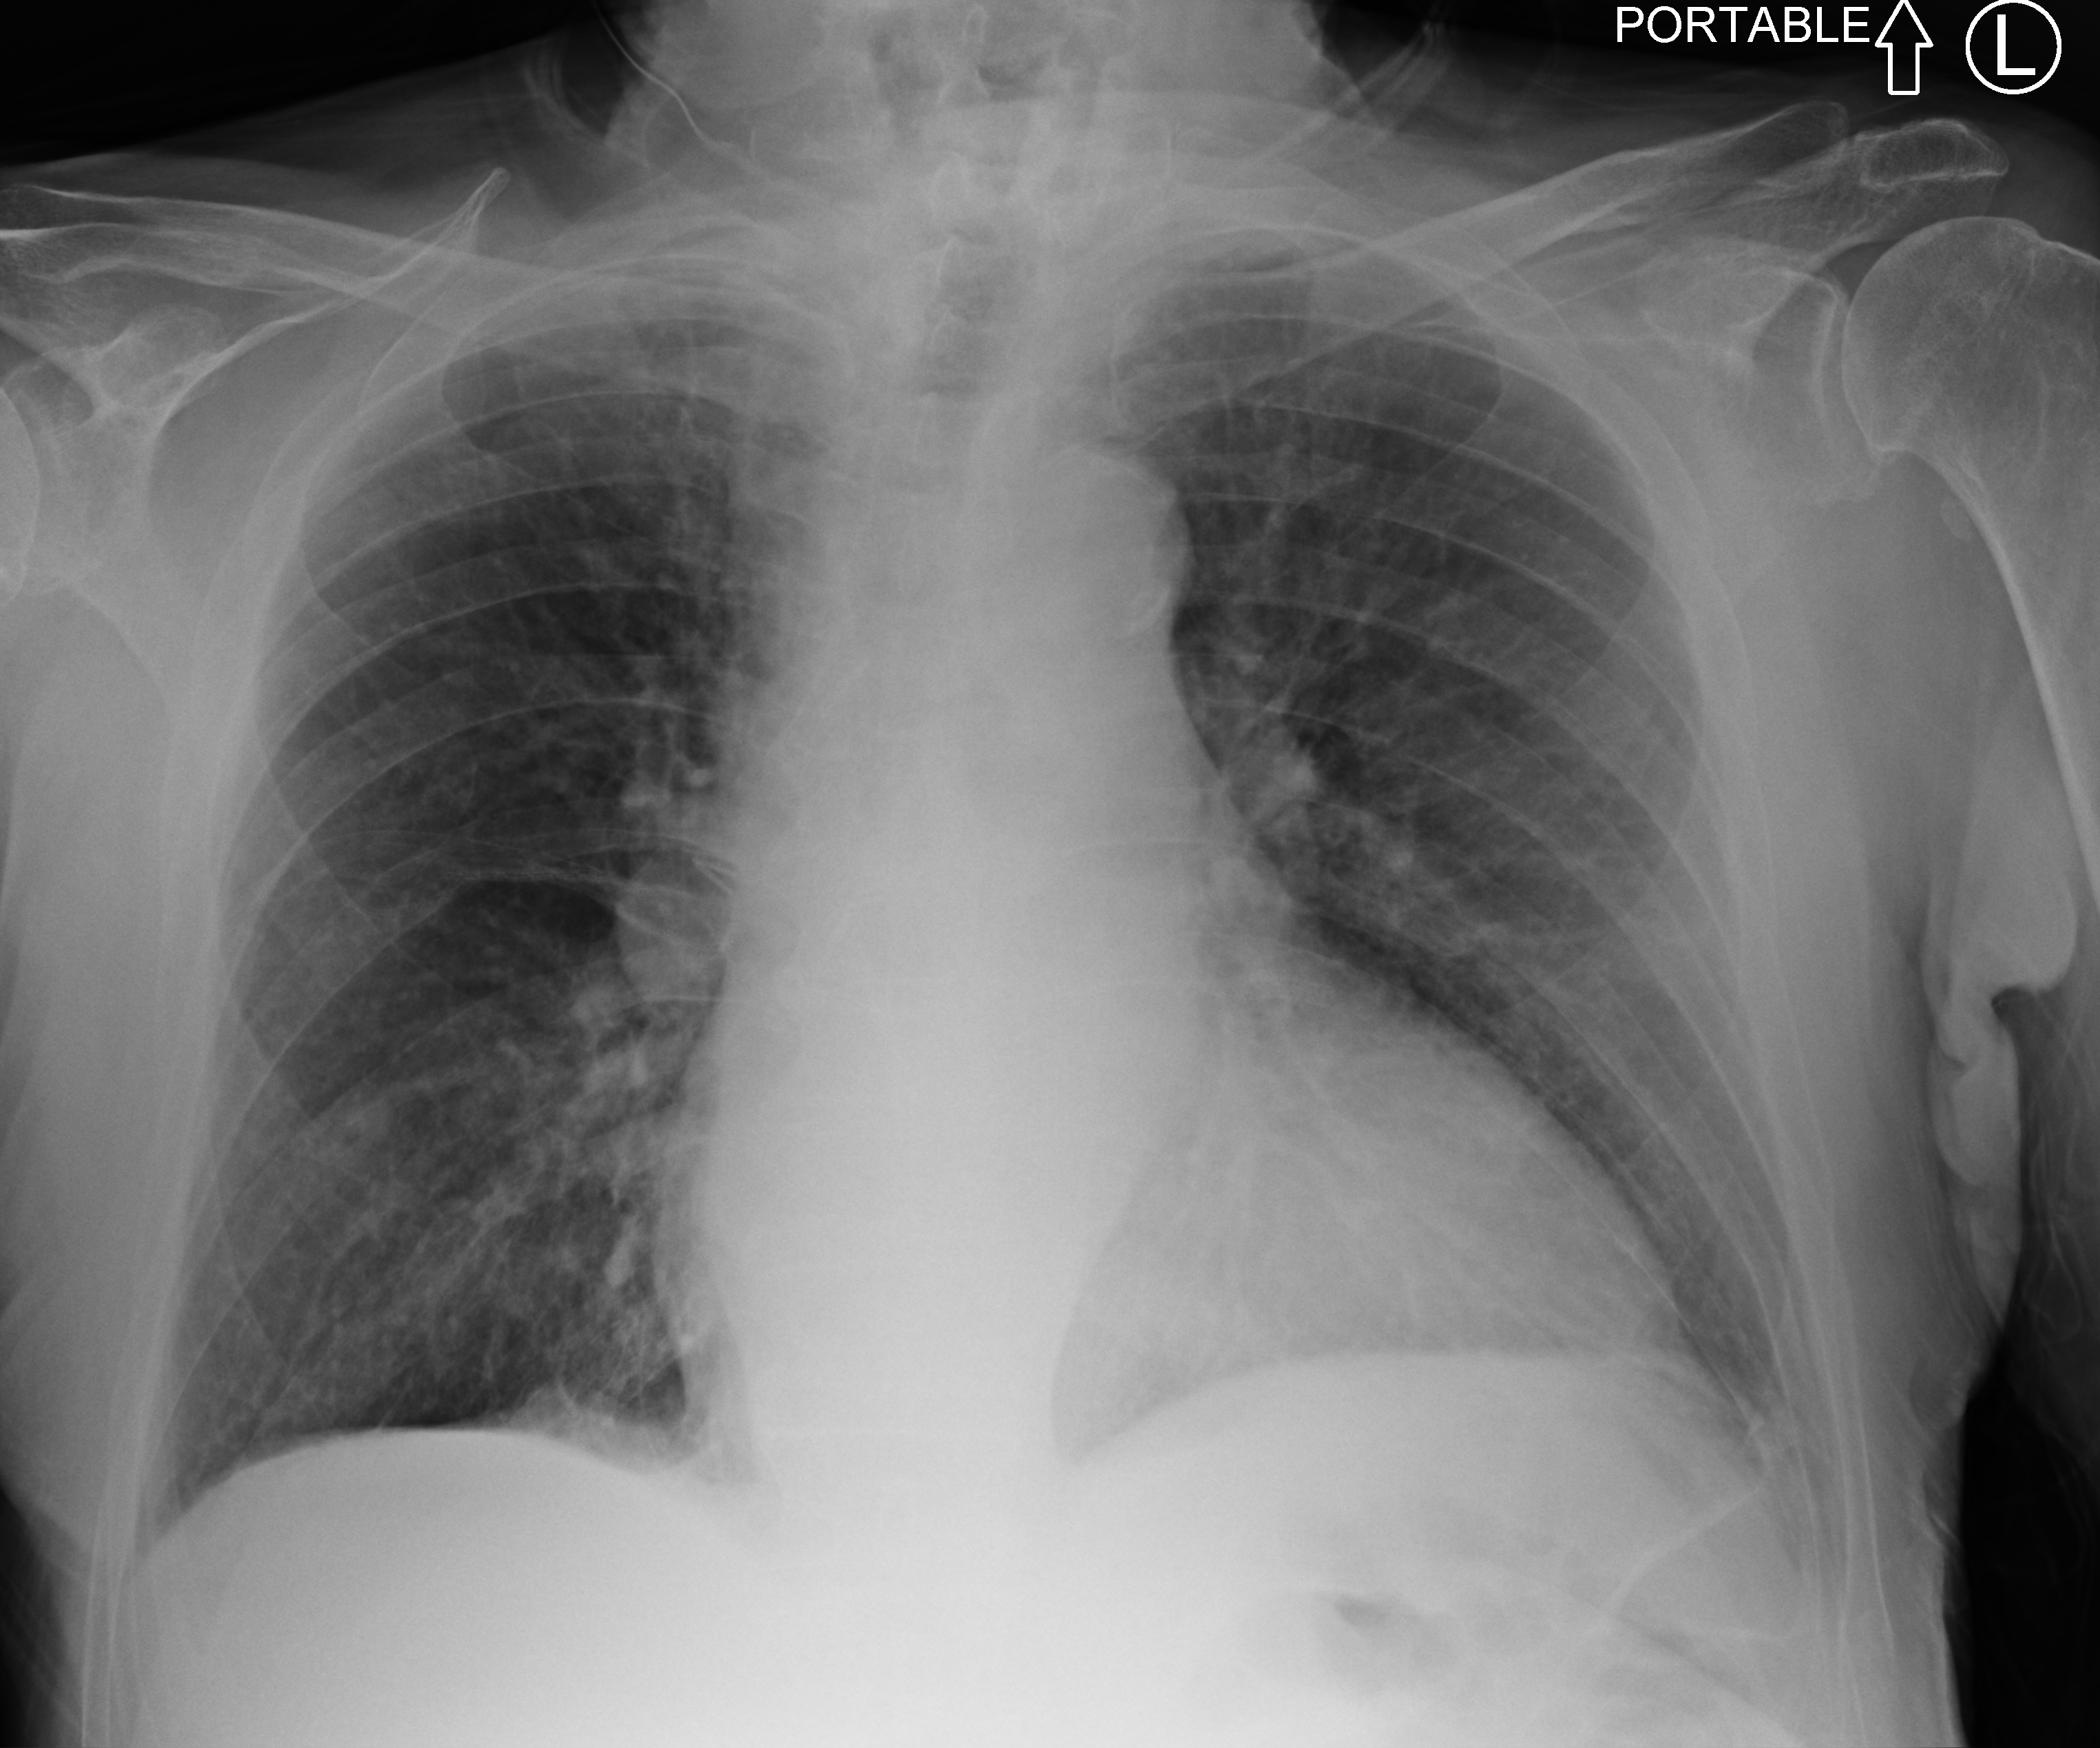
Chest X-ray, frontal view.
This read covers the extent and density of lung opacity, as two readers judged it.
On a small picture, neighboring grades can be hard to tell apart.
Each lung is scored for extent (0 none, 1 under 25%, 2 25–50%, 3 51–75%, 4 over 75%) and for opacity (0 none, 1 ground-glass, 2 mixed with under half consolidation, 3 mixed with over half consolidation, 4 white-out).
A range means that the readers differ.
Right lung extent 1, opacity 1; left lung extent 0–1, opacity 0–1. Mean totals: extent 1.5 of 8, opacity 1.5 of 8.